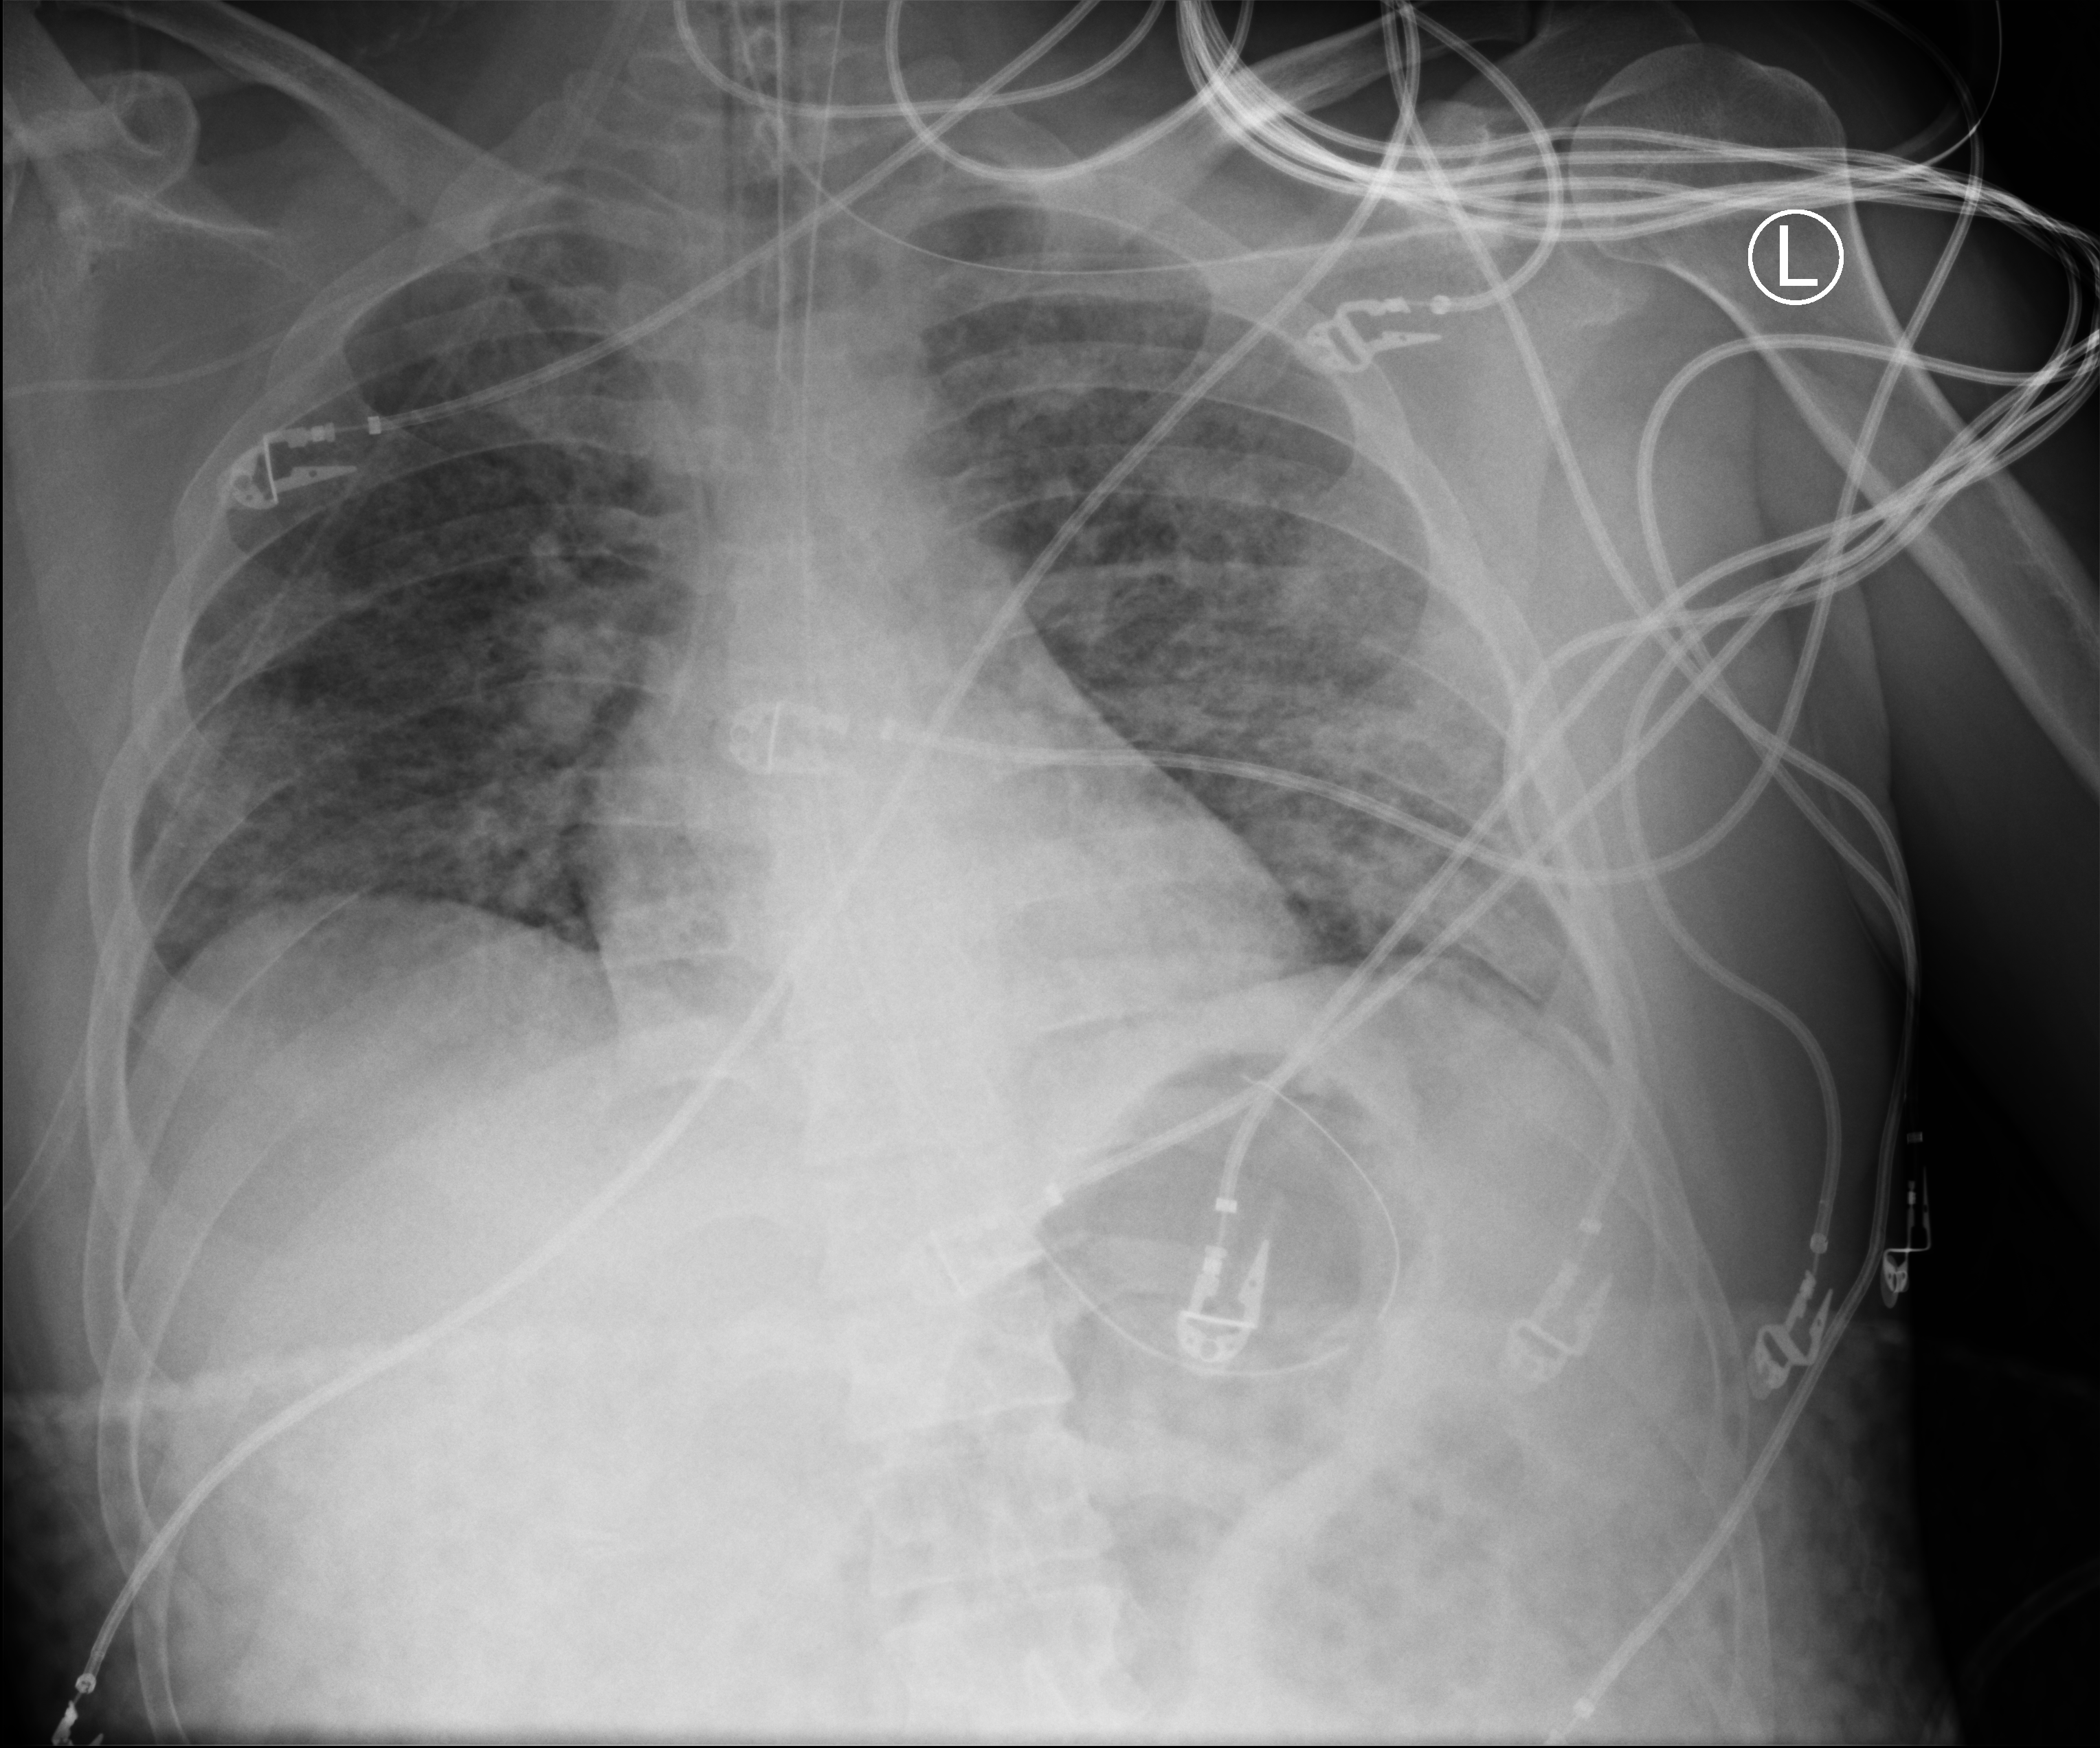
Frontal chest radiograph.
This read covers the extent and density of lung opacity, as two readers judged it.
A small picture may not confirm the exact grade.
Right lung: one reader saw ground-glass opacity, involving over 75%; the other saw mixed opacity, mostly ground-glass, involving over 75%. Left lung: mixed opacity, mostly ground-glass, involving over 75%.